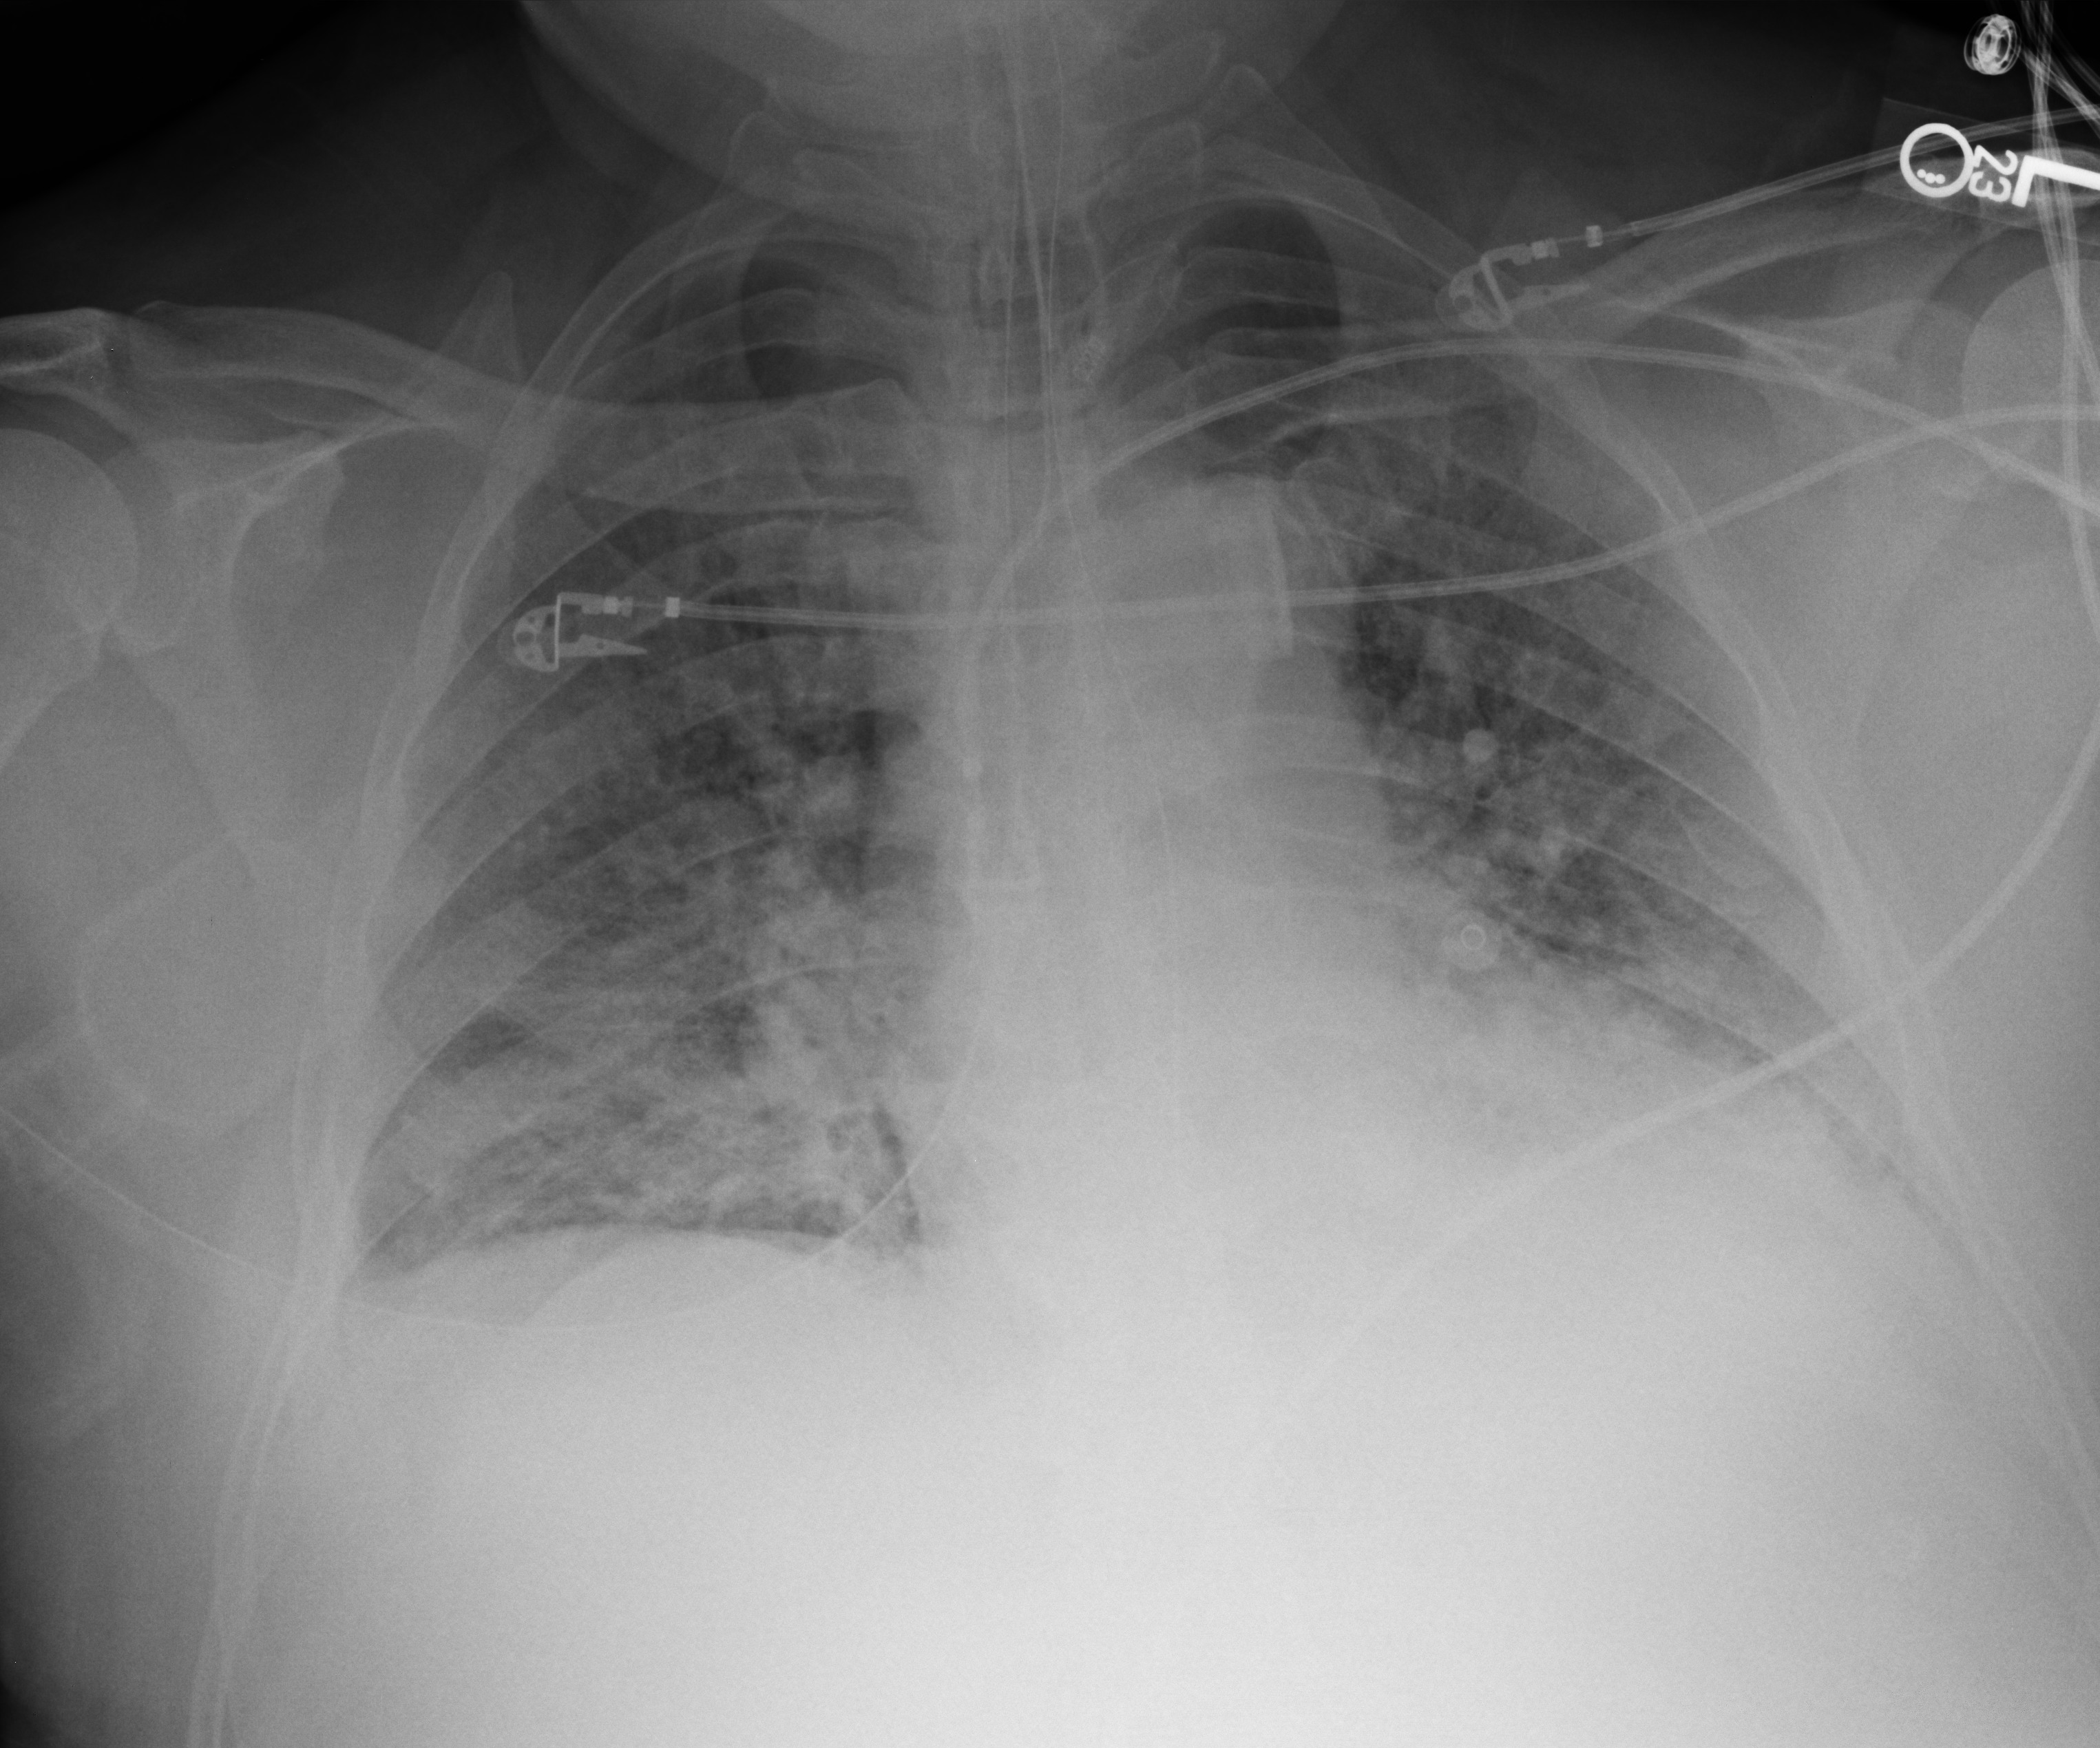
Chest X-ray, frontal view.
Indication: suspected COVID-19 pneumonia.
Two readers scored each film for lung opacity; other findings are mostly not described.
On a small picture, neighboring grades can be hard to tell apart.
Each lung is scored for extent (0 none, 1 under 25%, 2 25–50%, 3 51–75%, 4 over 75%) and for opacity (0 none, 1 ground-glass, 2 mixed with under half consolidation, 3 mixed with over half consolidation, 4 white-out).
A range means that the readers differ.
Right lung extent 2–3, opacity 1–2; left lung extent 2–3, opacity 2–3. Mean totals: extent 5 of 8, opacity 4 of 8.